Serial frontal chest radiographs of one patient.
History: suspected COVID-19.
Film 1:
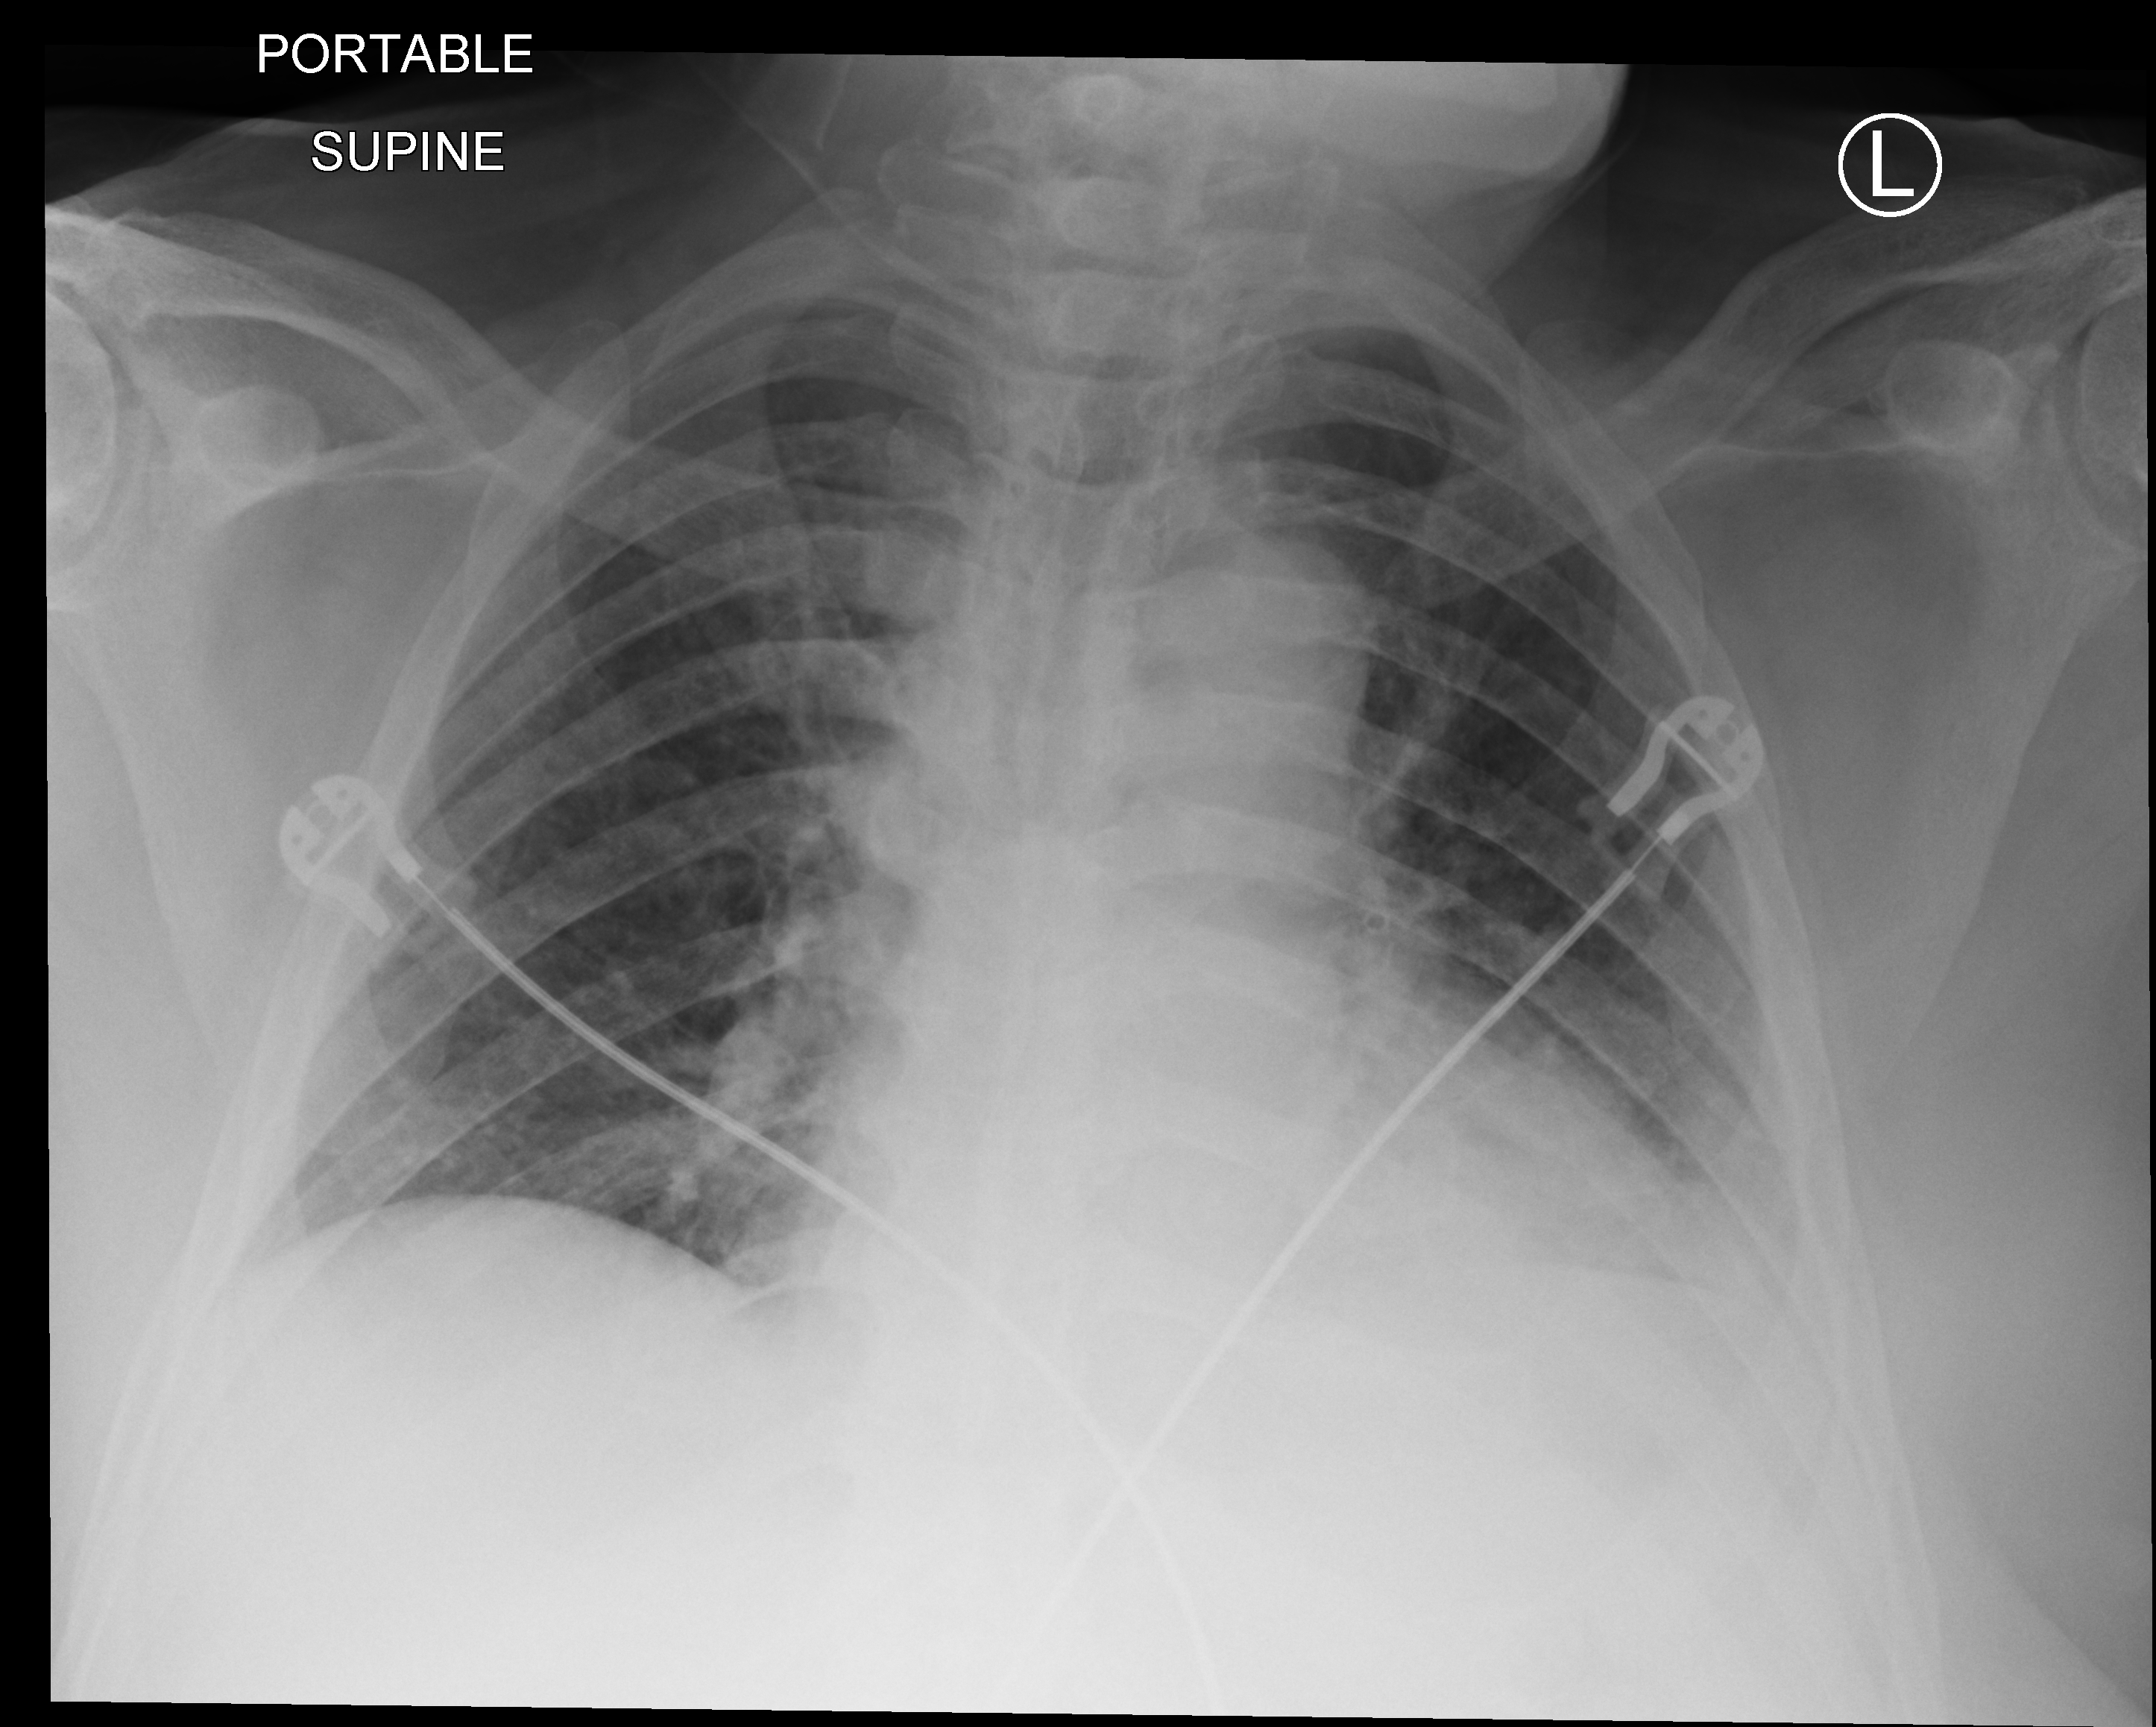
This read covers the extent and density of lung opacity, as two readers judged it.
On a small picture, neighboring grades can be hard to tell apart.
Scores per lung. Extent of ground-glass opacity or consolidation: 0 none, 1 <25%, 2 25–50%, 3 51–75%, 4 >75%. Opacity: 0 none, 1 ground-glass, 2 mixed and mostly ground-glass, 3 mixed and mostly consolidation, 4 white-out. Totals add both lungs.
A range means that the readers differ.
Right lung extent 0, opacity 0; left lung extent 1, opacity 1–2. Mean totals: extent 1 of 8, opacity 1.5 of 8.
Note: small left pleural effusion with subjacent atelectasis.
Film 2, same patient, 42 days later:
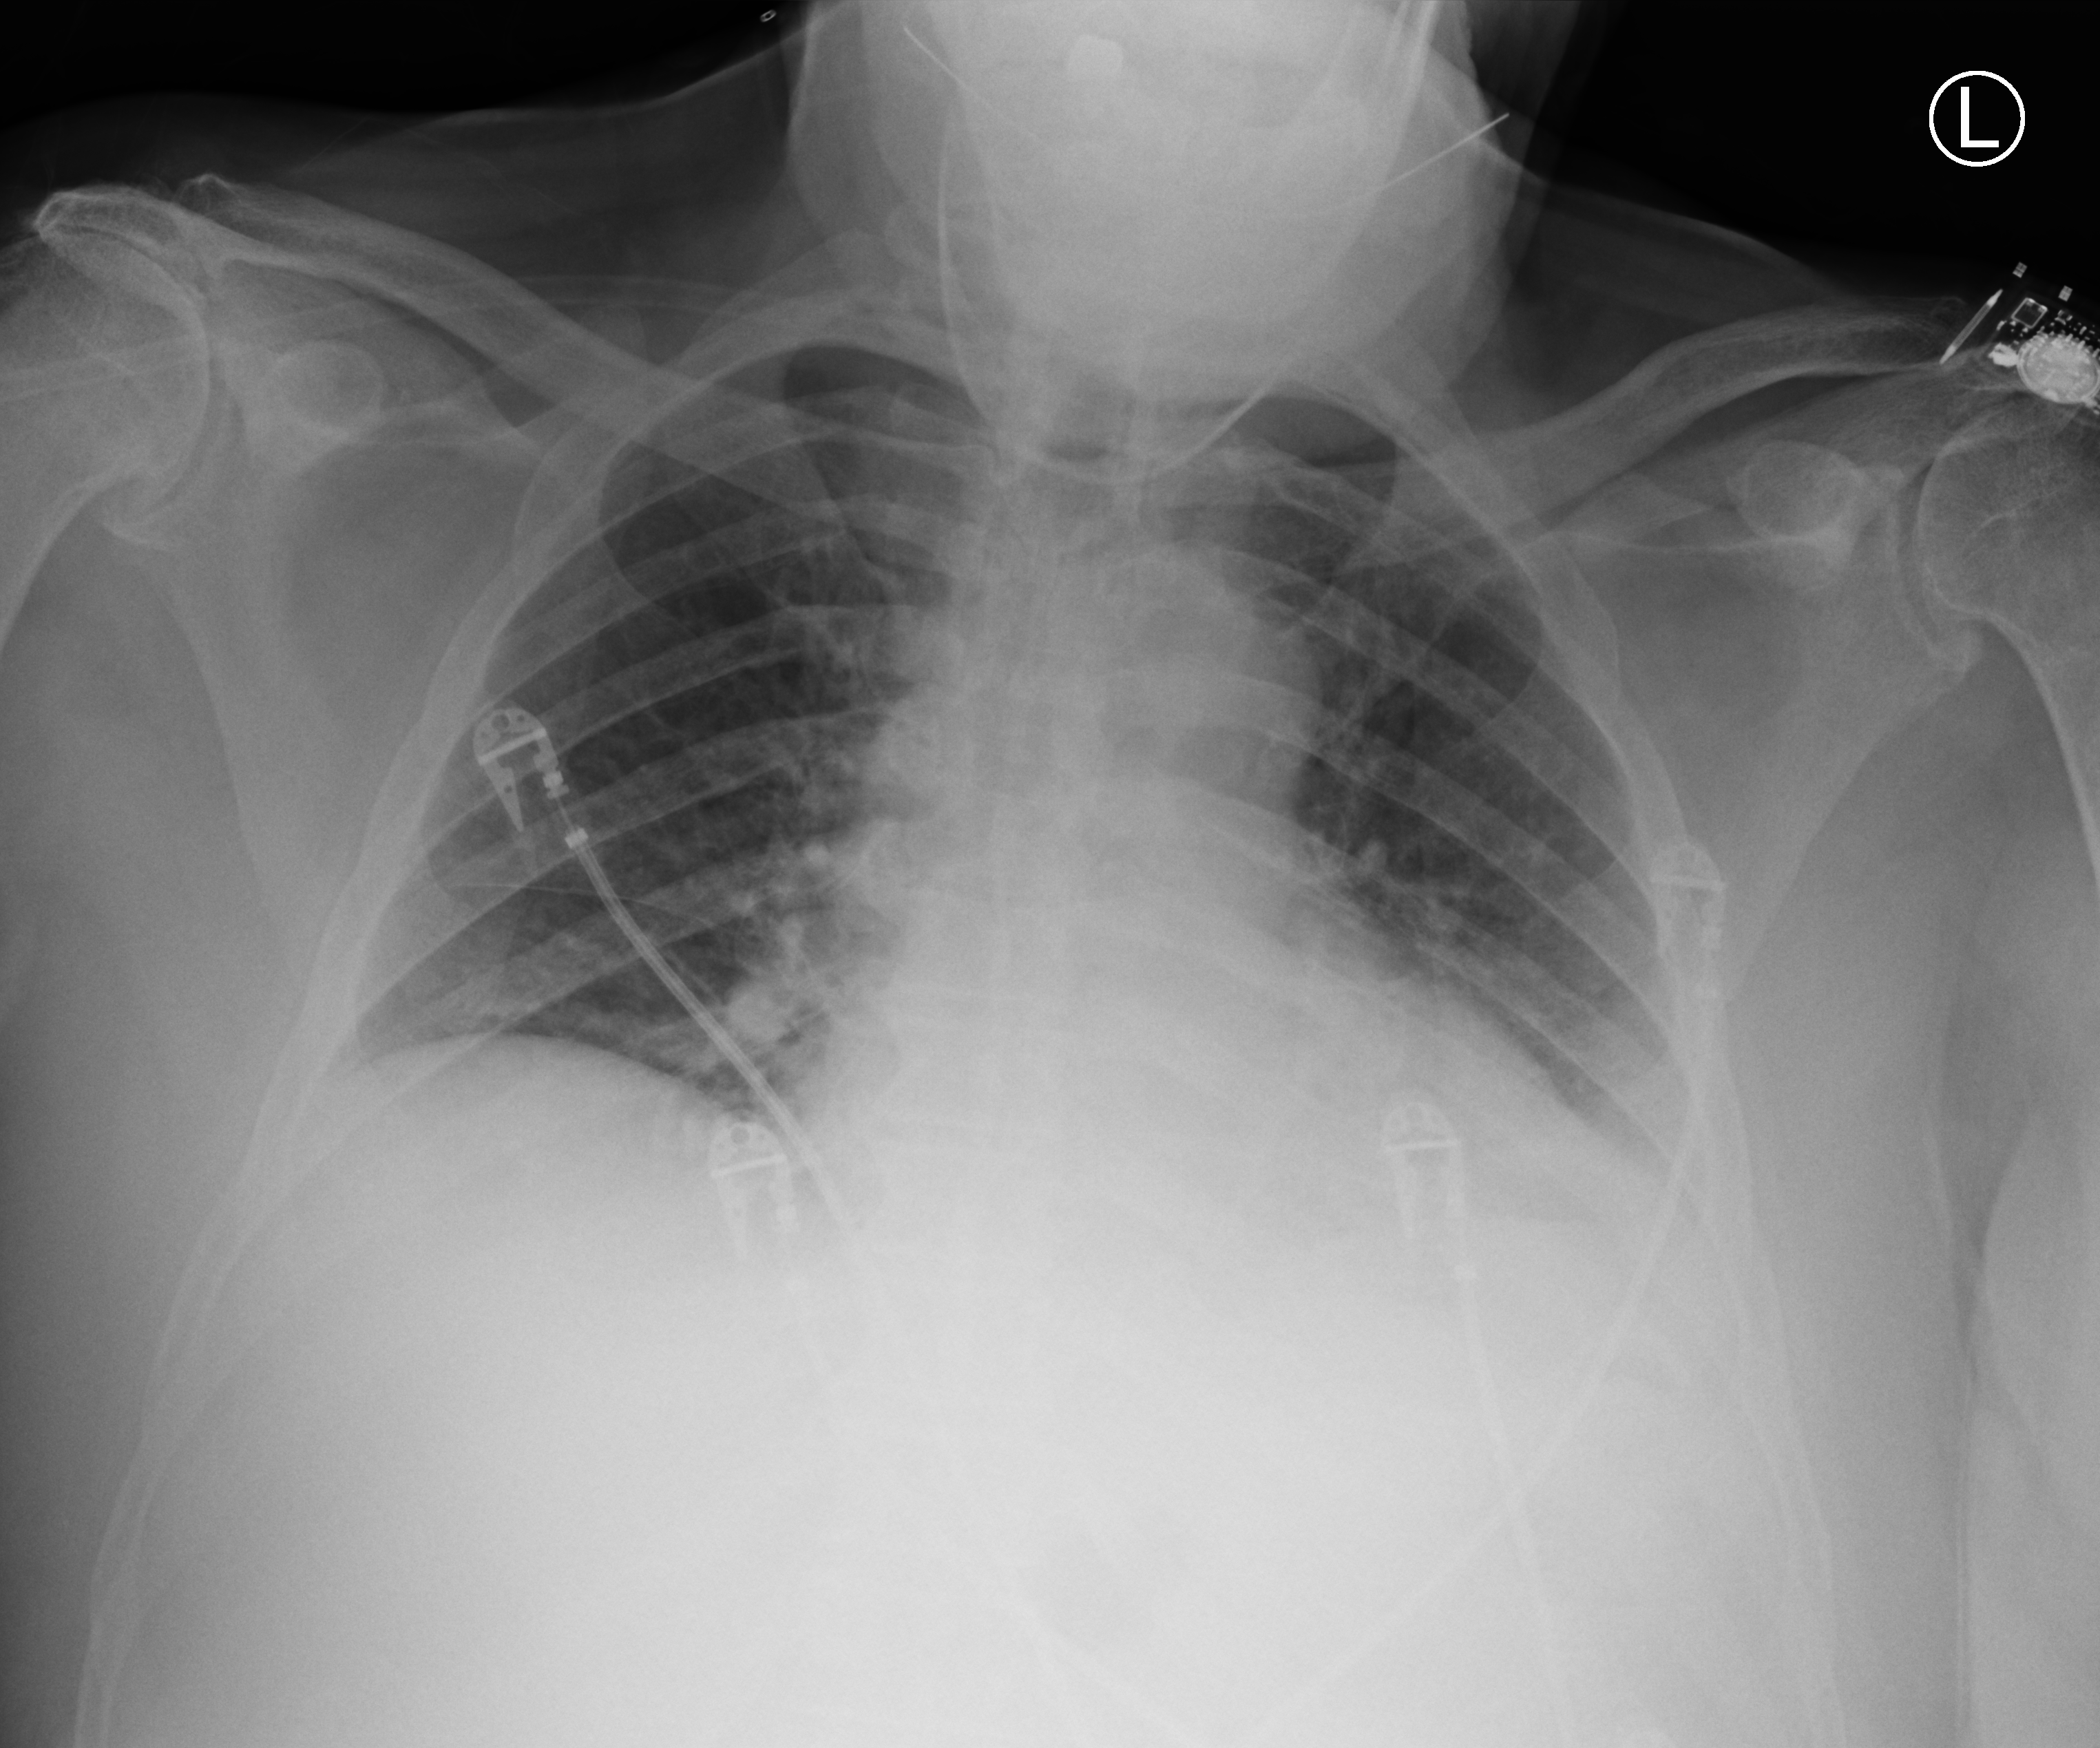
Right lung extent 0, opacity 0; left lung extent 1, opacity 2. Mean totals: extent 1 of 8, opacity 2 of 8.
Note: small left pleural effusion with subjacent atelectasis.
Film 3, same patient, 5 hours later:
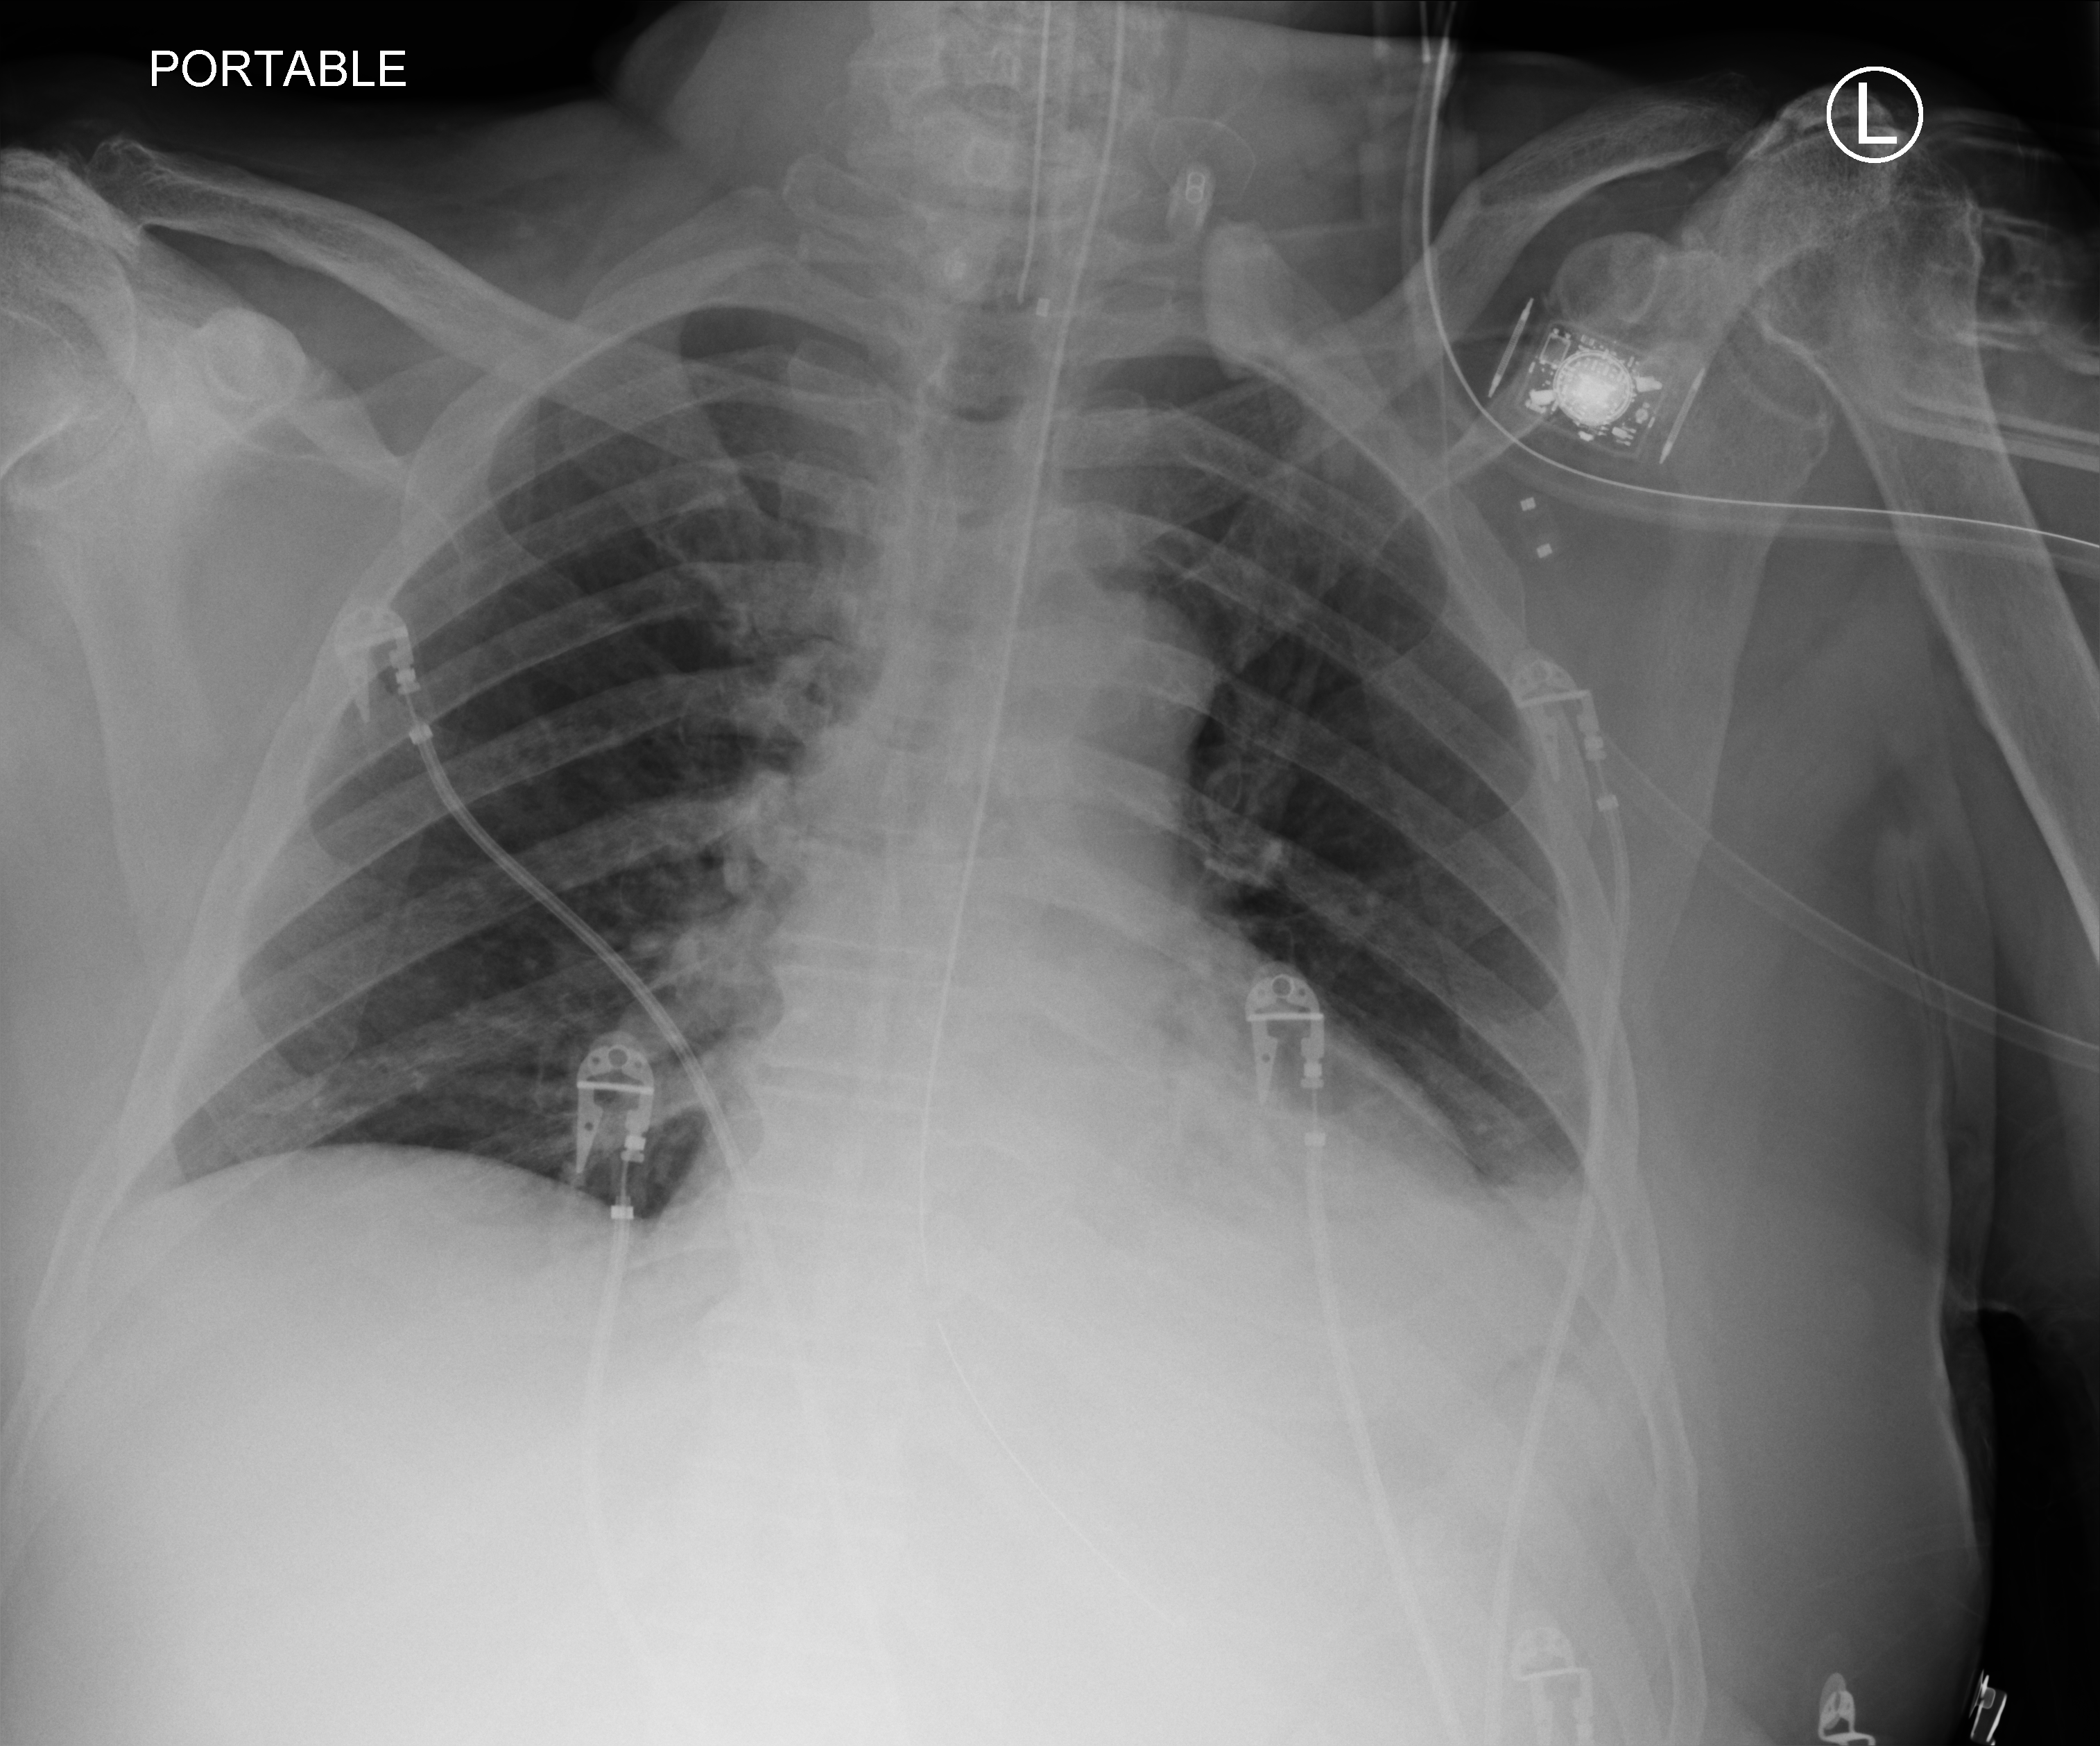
Right lung extent 0, opacity 0; left lung extent 1, opacity 2. Mean totals: extent 1 of 8, opacity 2 of 8.
Note: small left pleural effusion with subjacent atelectasis.
Mean total extent is 1 of 8 on both the first and the last film.